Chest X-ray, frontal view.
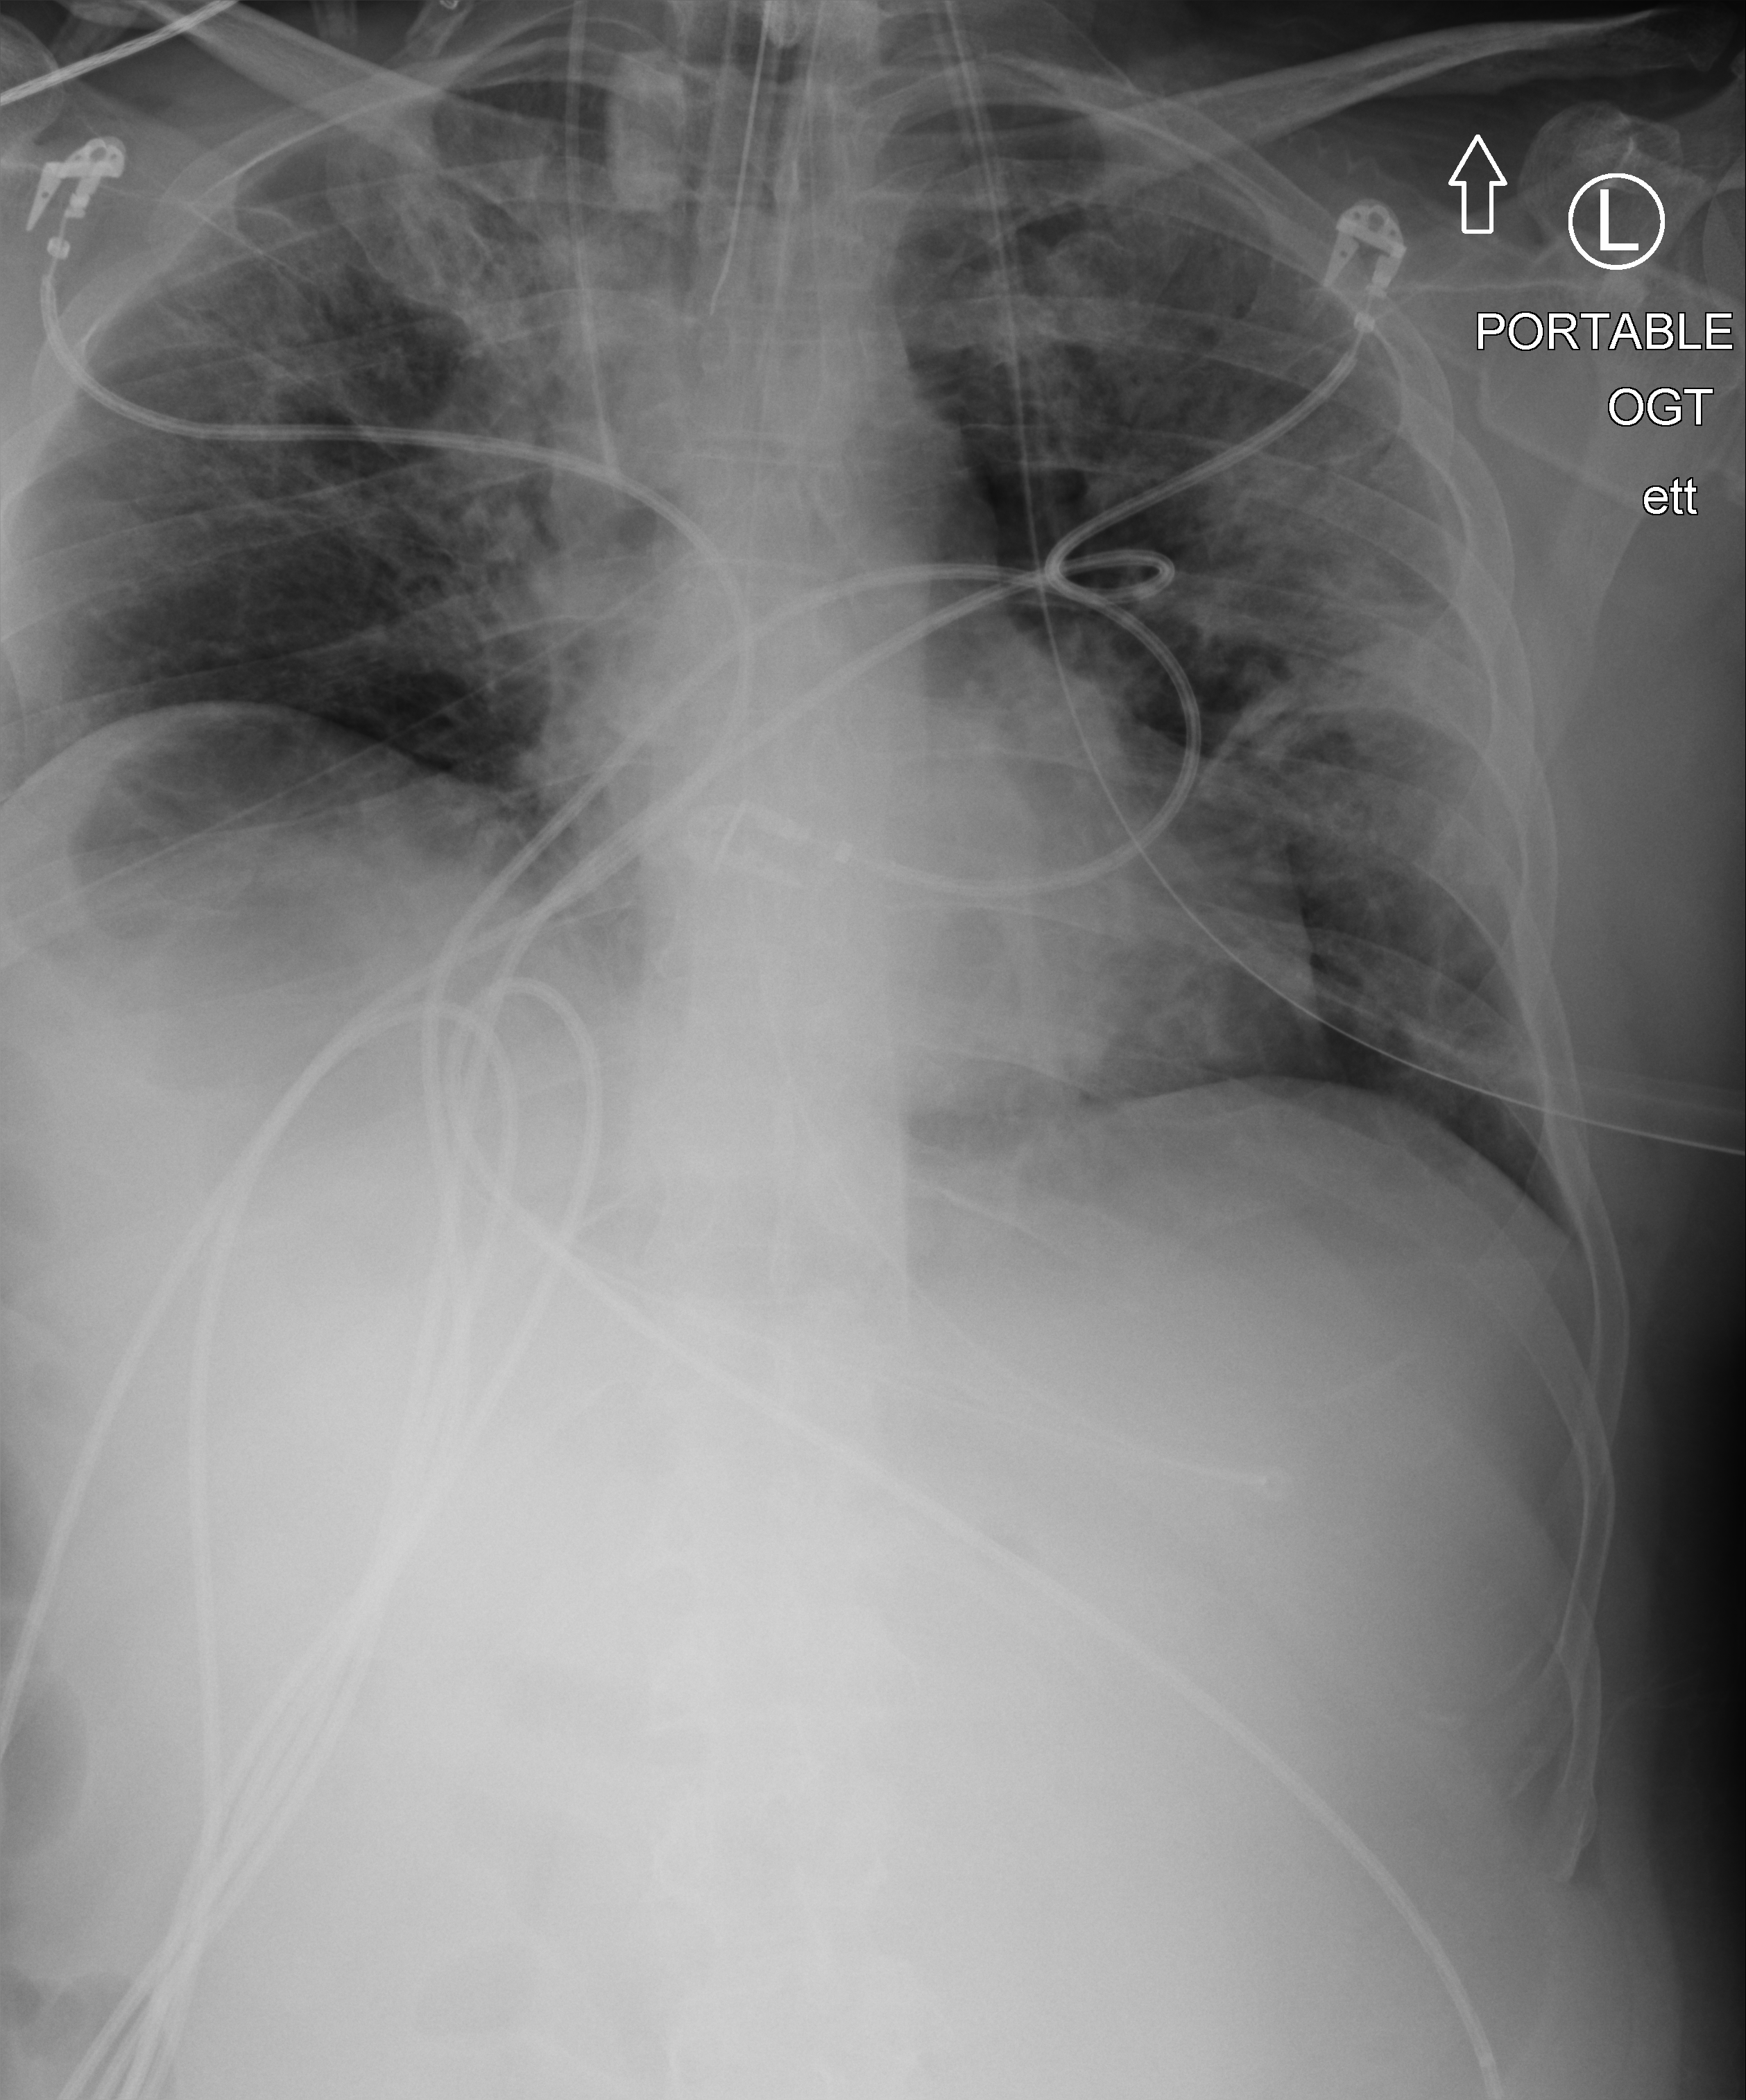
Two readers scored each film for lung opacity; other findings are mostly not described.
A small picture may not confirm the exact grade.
Right lung: mixed opacity, mostly ground-glass, involving over 75%. Left lung: mixed opacity, mostly ground-glass, involving over 75%.